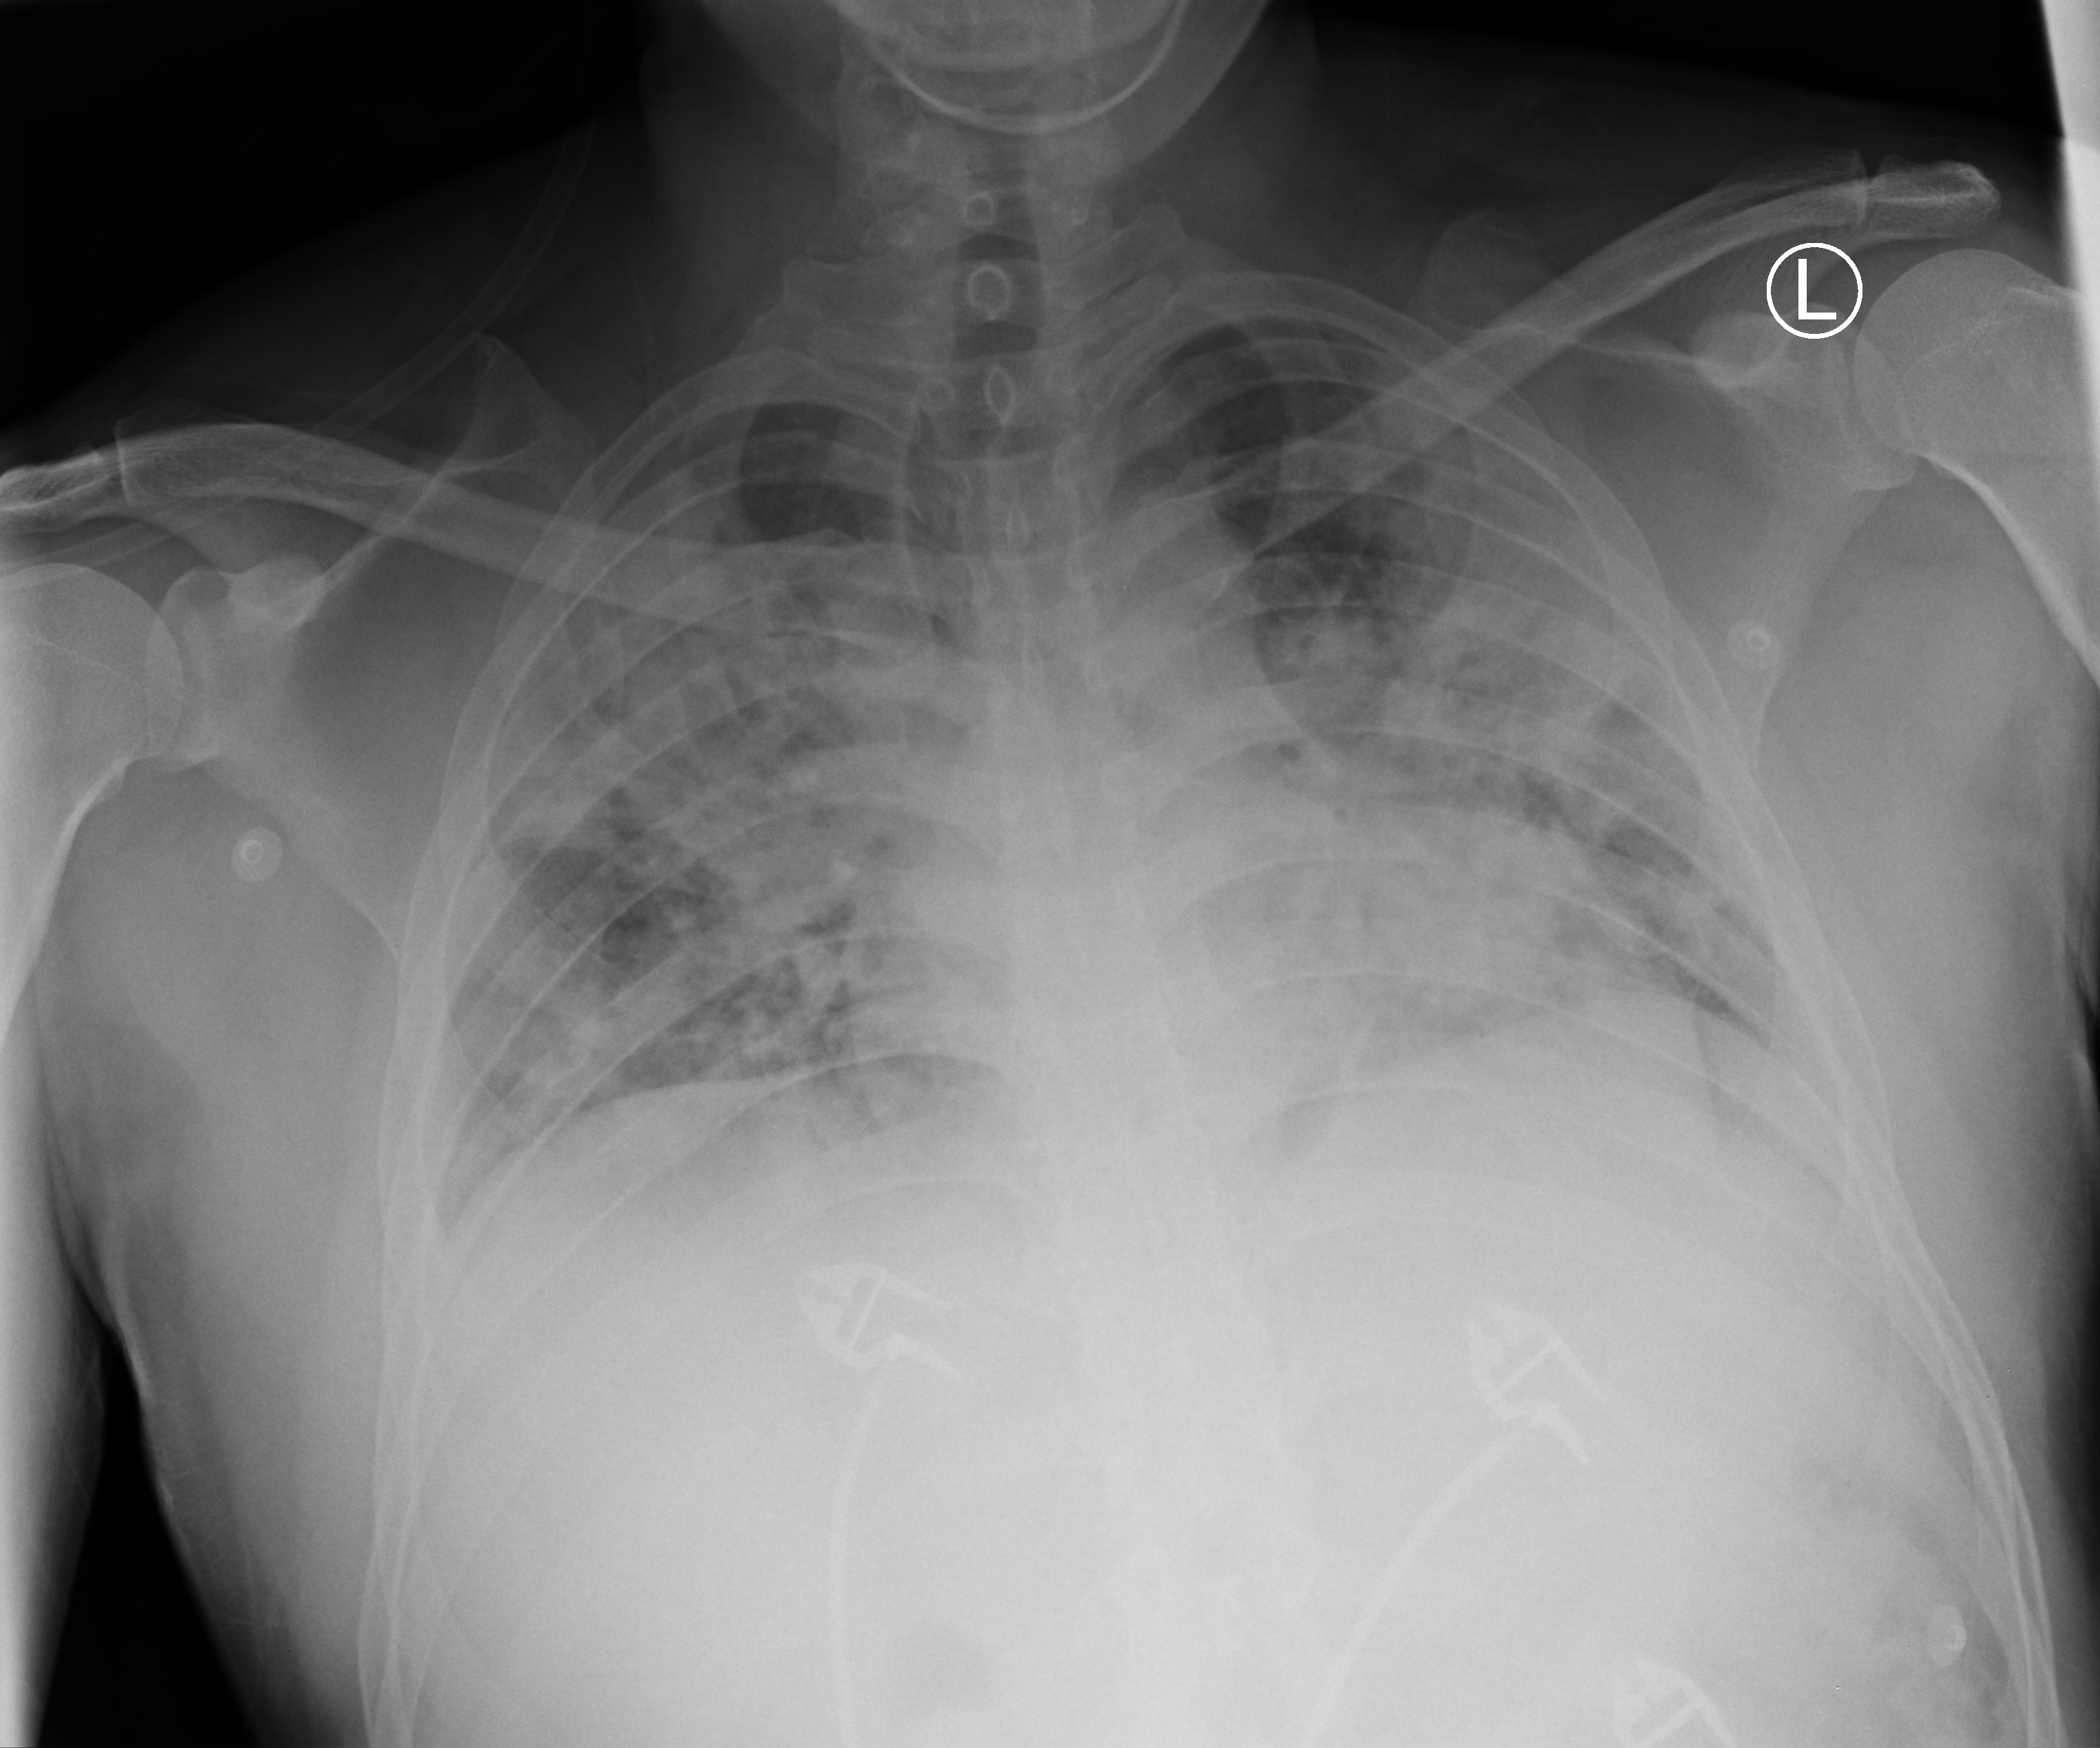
Chest X-ray, frontal view.
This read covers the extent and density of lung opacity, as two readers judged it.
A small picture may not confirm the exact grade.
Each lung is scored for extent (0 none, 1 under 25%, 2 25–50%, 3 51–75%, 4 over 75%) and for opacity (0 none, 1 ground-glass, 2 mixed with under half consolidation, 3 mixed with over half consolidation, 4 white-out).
Reader 1: extent right 3, left 3 (total 6); opacity right 3, left 3 (total 6).
Reader 2: extent right 4, left 4 (total 8); opacity right 3, left 3 (total 6).